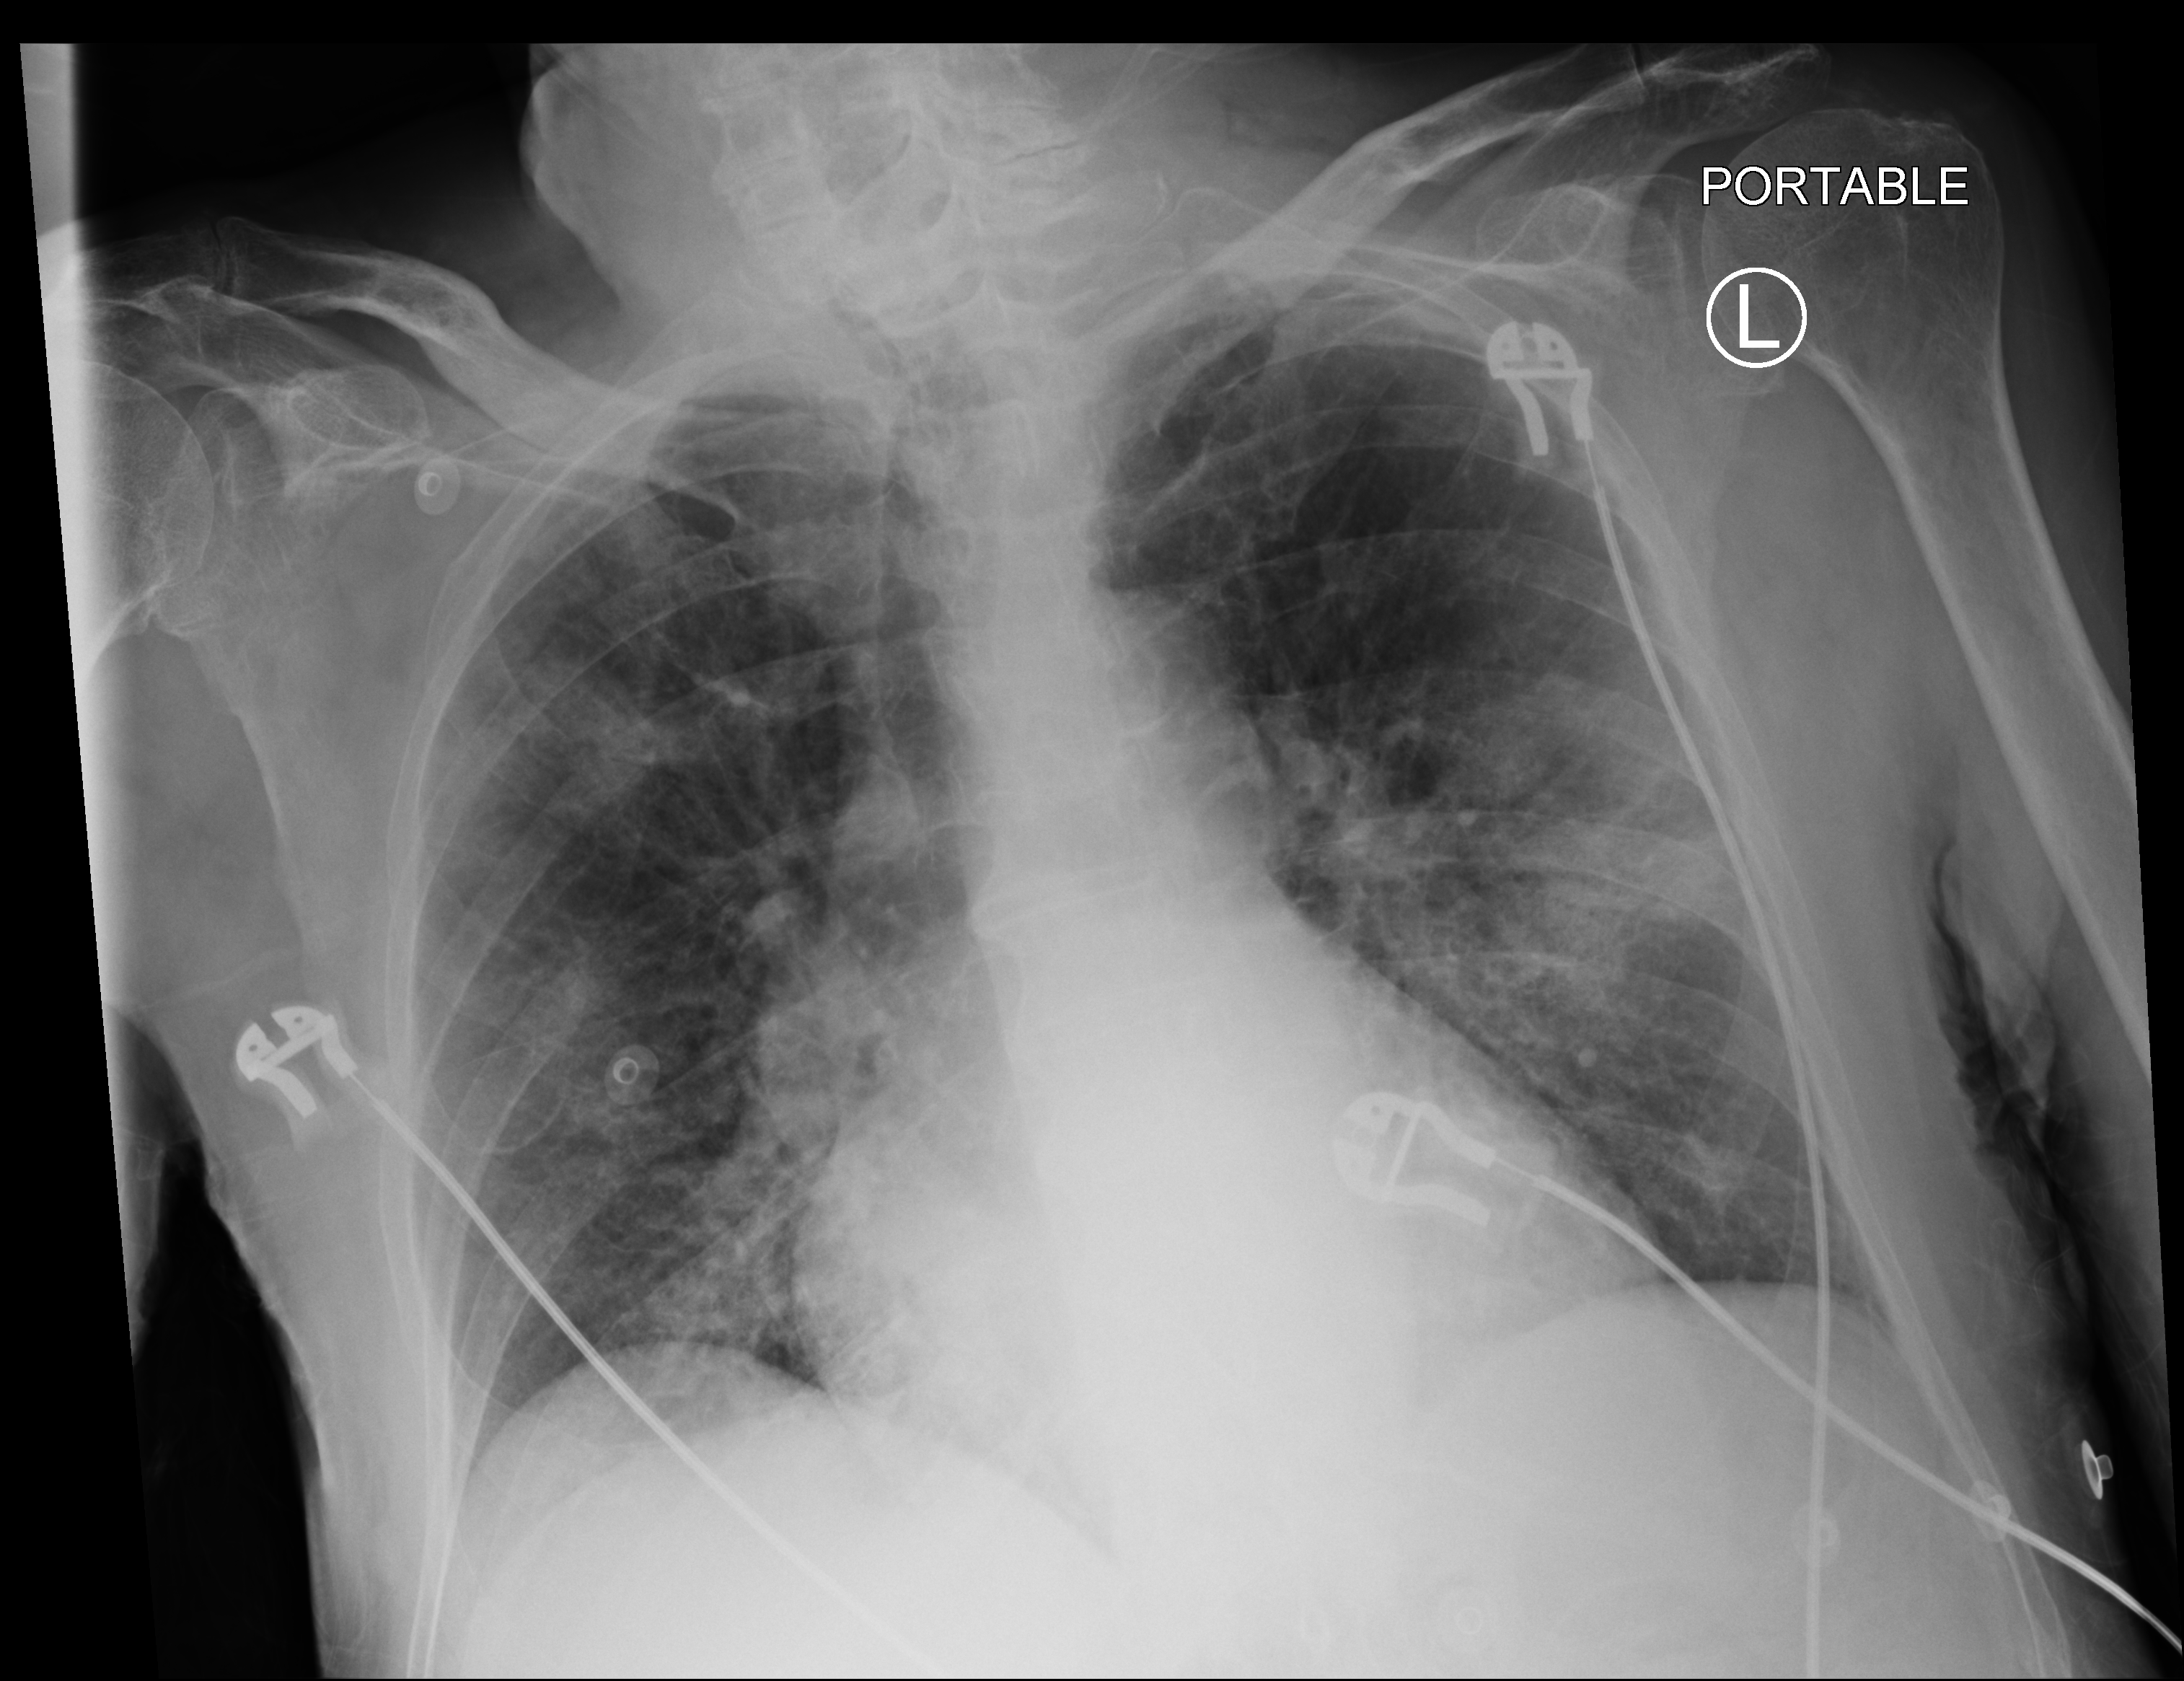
Frontal chest film.
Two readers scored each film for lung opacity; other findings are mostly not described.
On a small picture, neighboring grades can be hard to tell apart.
Right lung: one reader saw ground-glass opacity, involving over 75%; the other saw mixed opacity, mostly ground-glass, involving over 75%. Left lung: one reader saw ground-glass opacity, involving 51–75%; the other saw mixed opacity, mostly ground-glass, involving 51–75%.